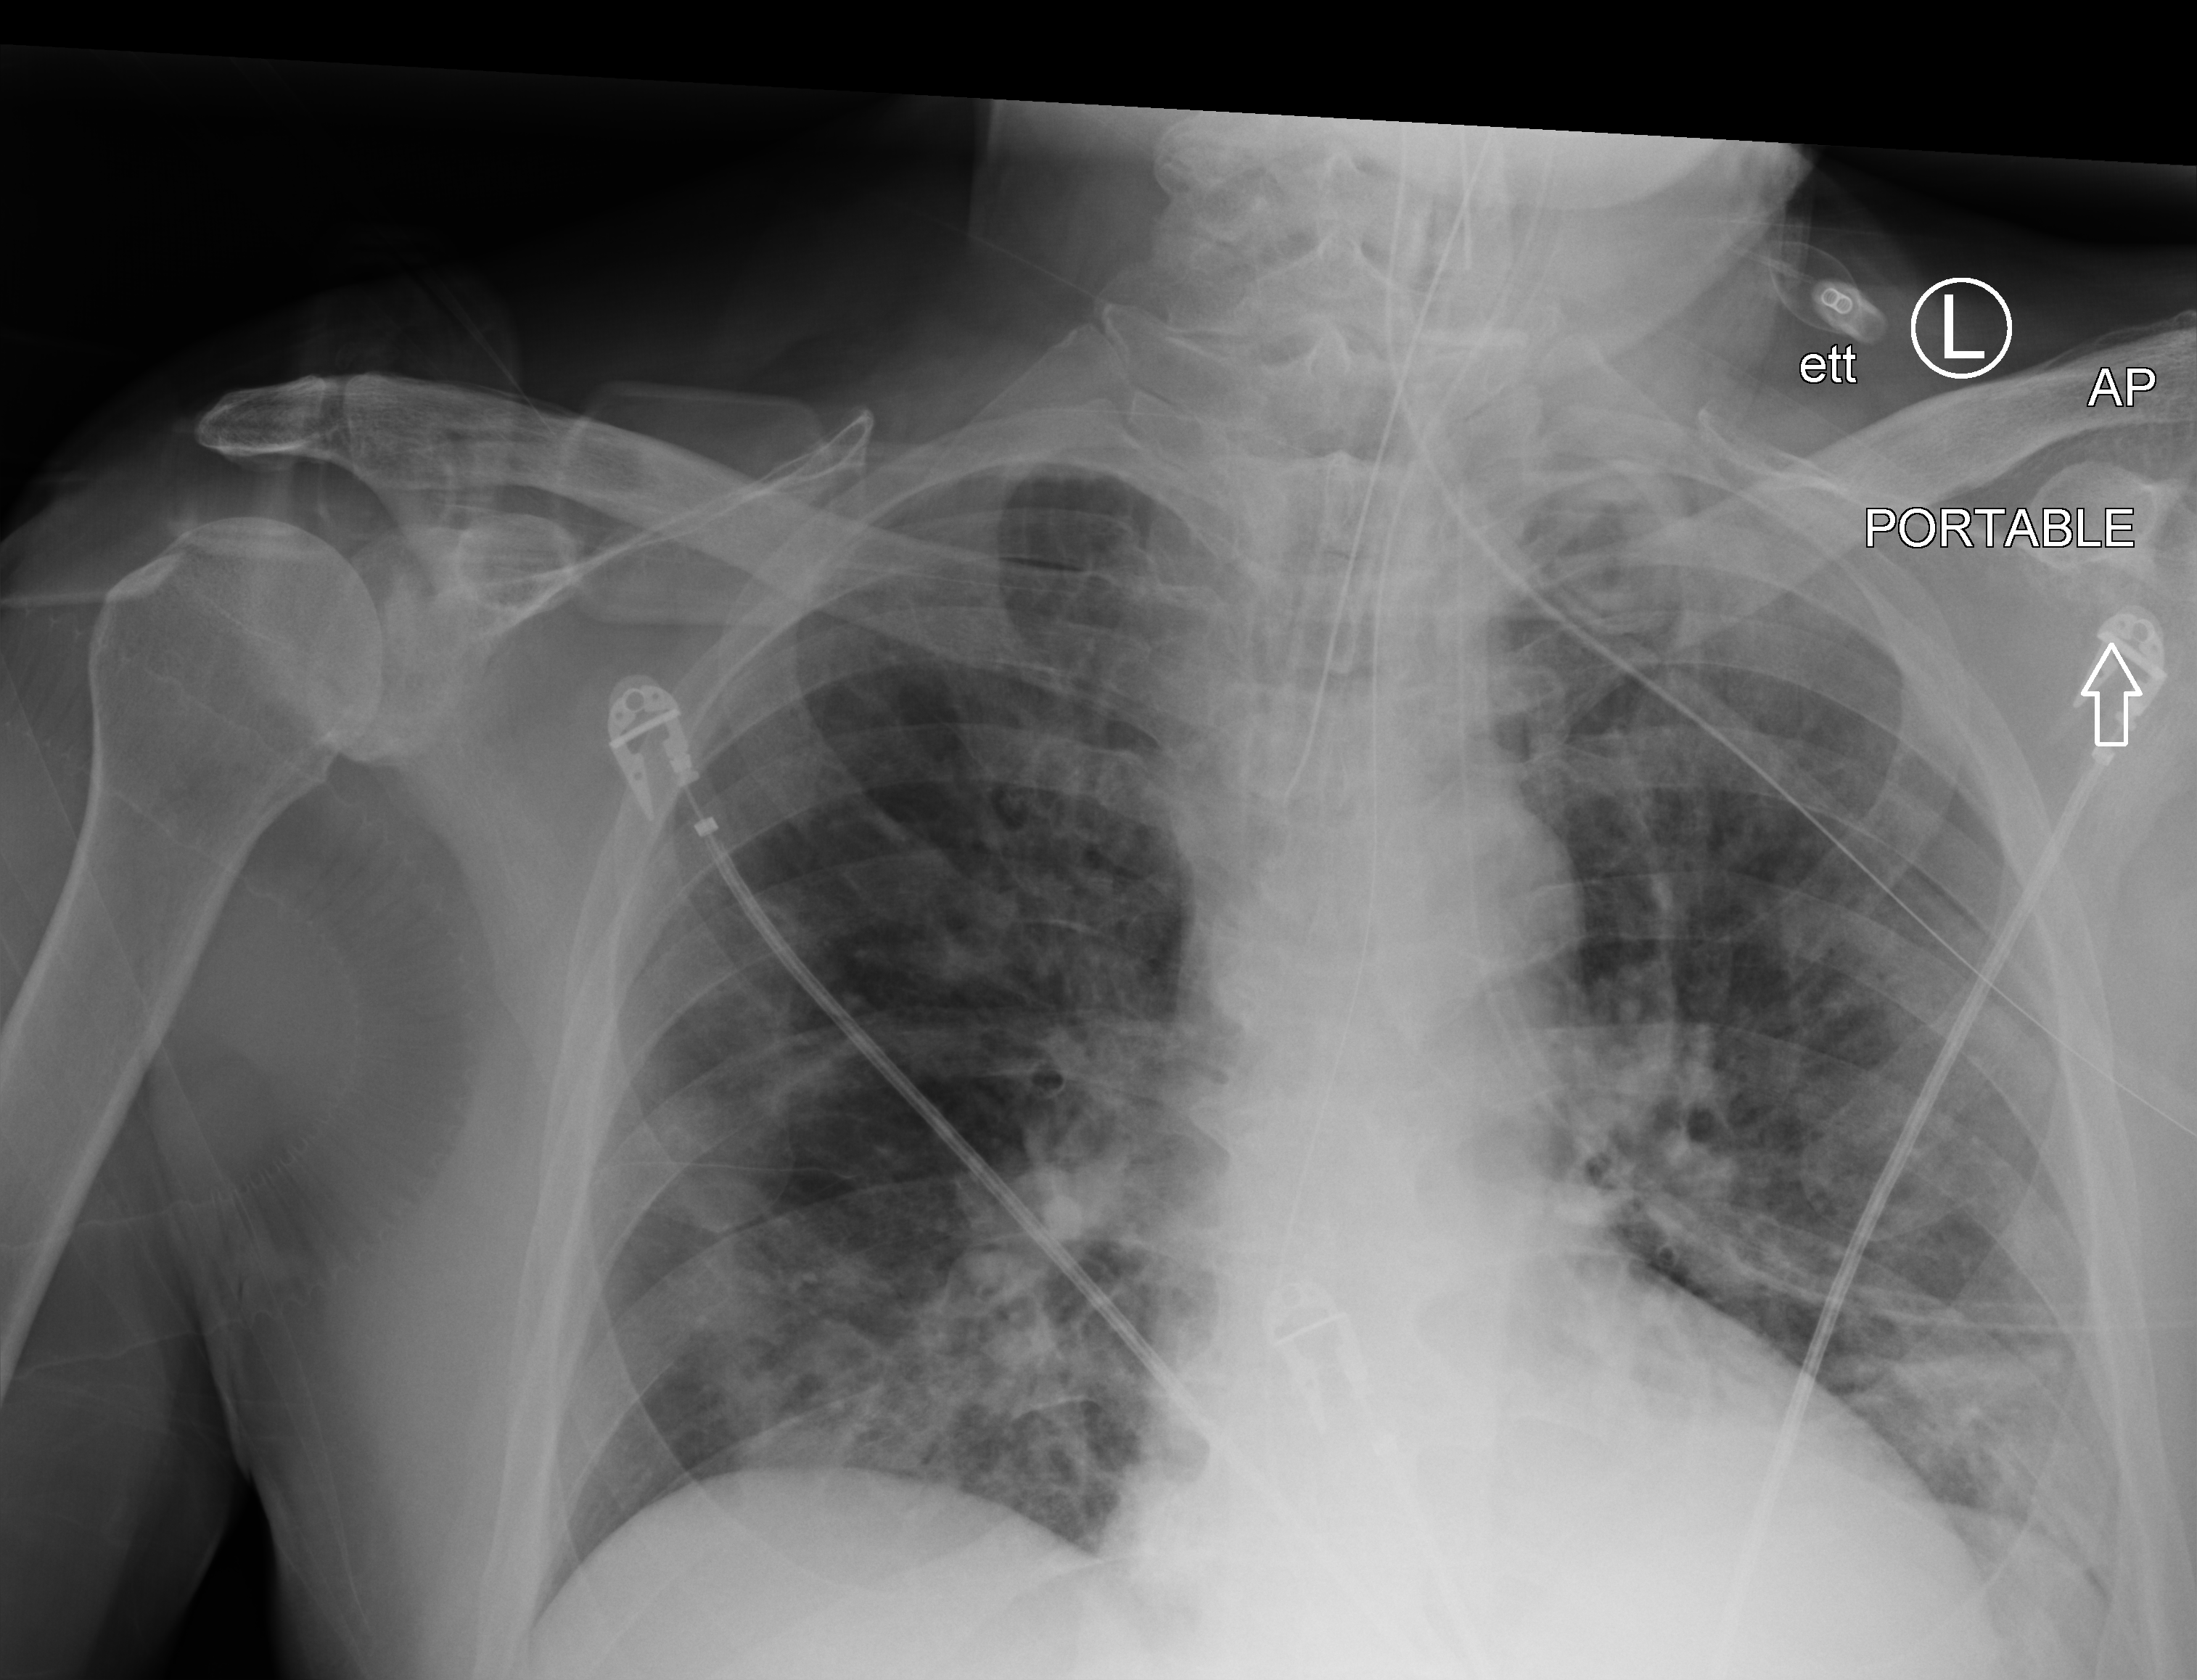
Chest X-ray, frontal view.
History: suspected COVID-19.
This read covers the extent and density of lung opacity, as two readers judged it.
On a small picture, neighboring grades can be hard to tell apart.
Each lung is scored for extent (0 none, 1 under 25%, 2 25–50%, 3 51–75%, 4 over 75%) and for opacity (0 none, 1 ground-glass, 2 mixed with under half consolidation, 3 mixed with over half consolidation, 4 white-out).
Reader 1: extent right 3, left 3 (total 6); opacity right 2, left 2 (total 4).
Reader 2: extent right 3, left 4 (total 7); opacity right 2, left 2 (total 4).